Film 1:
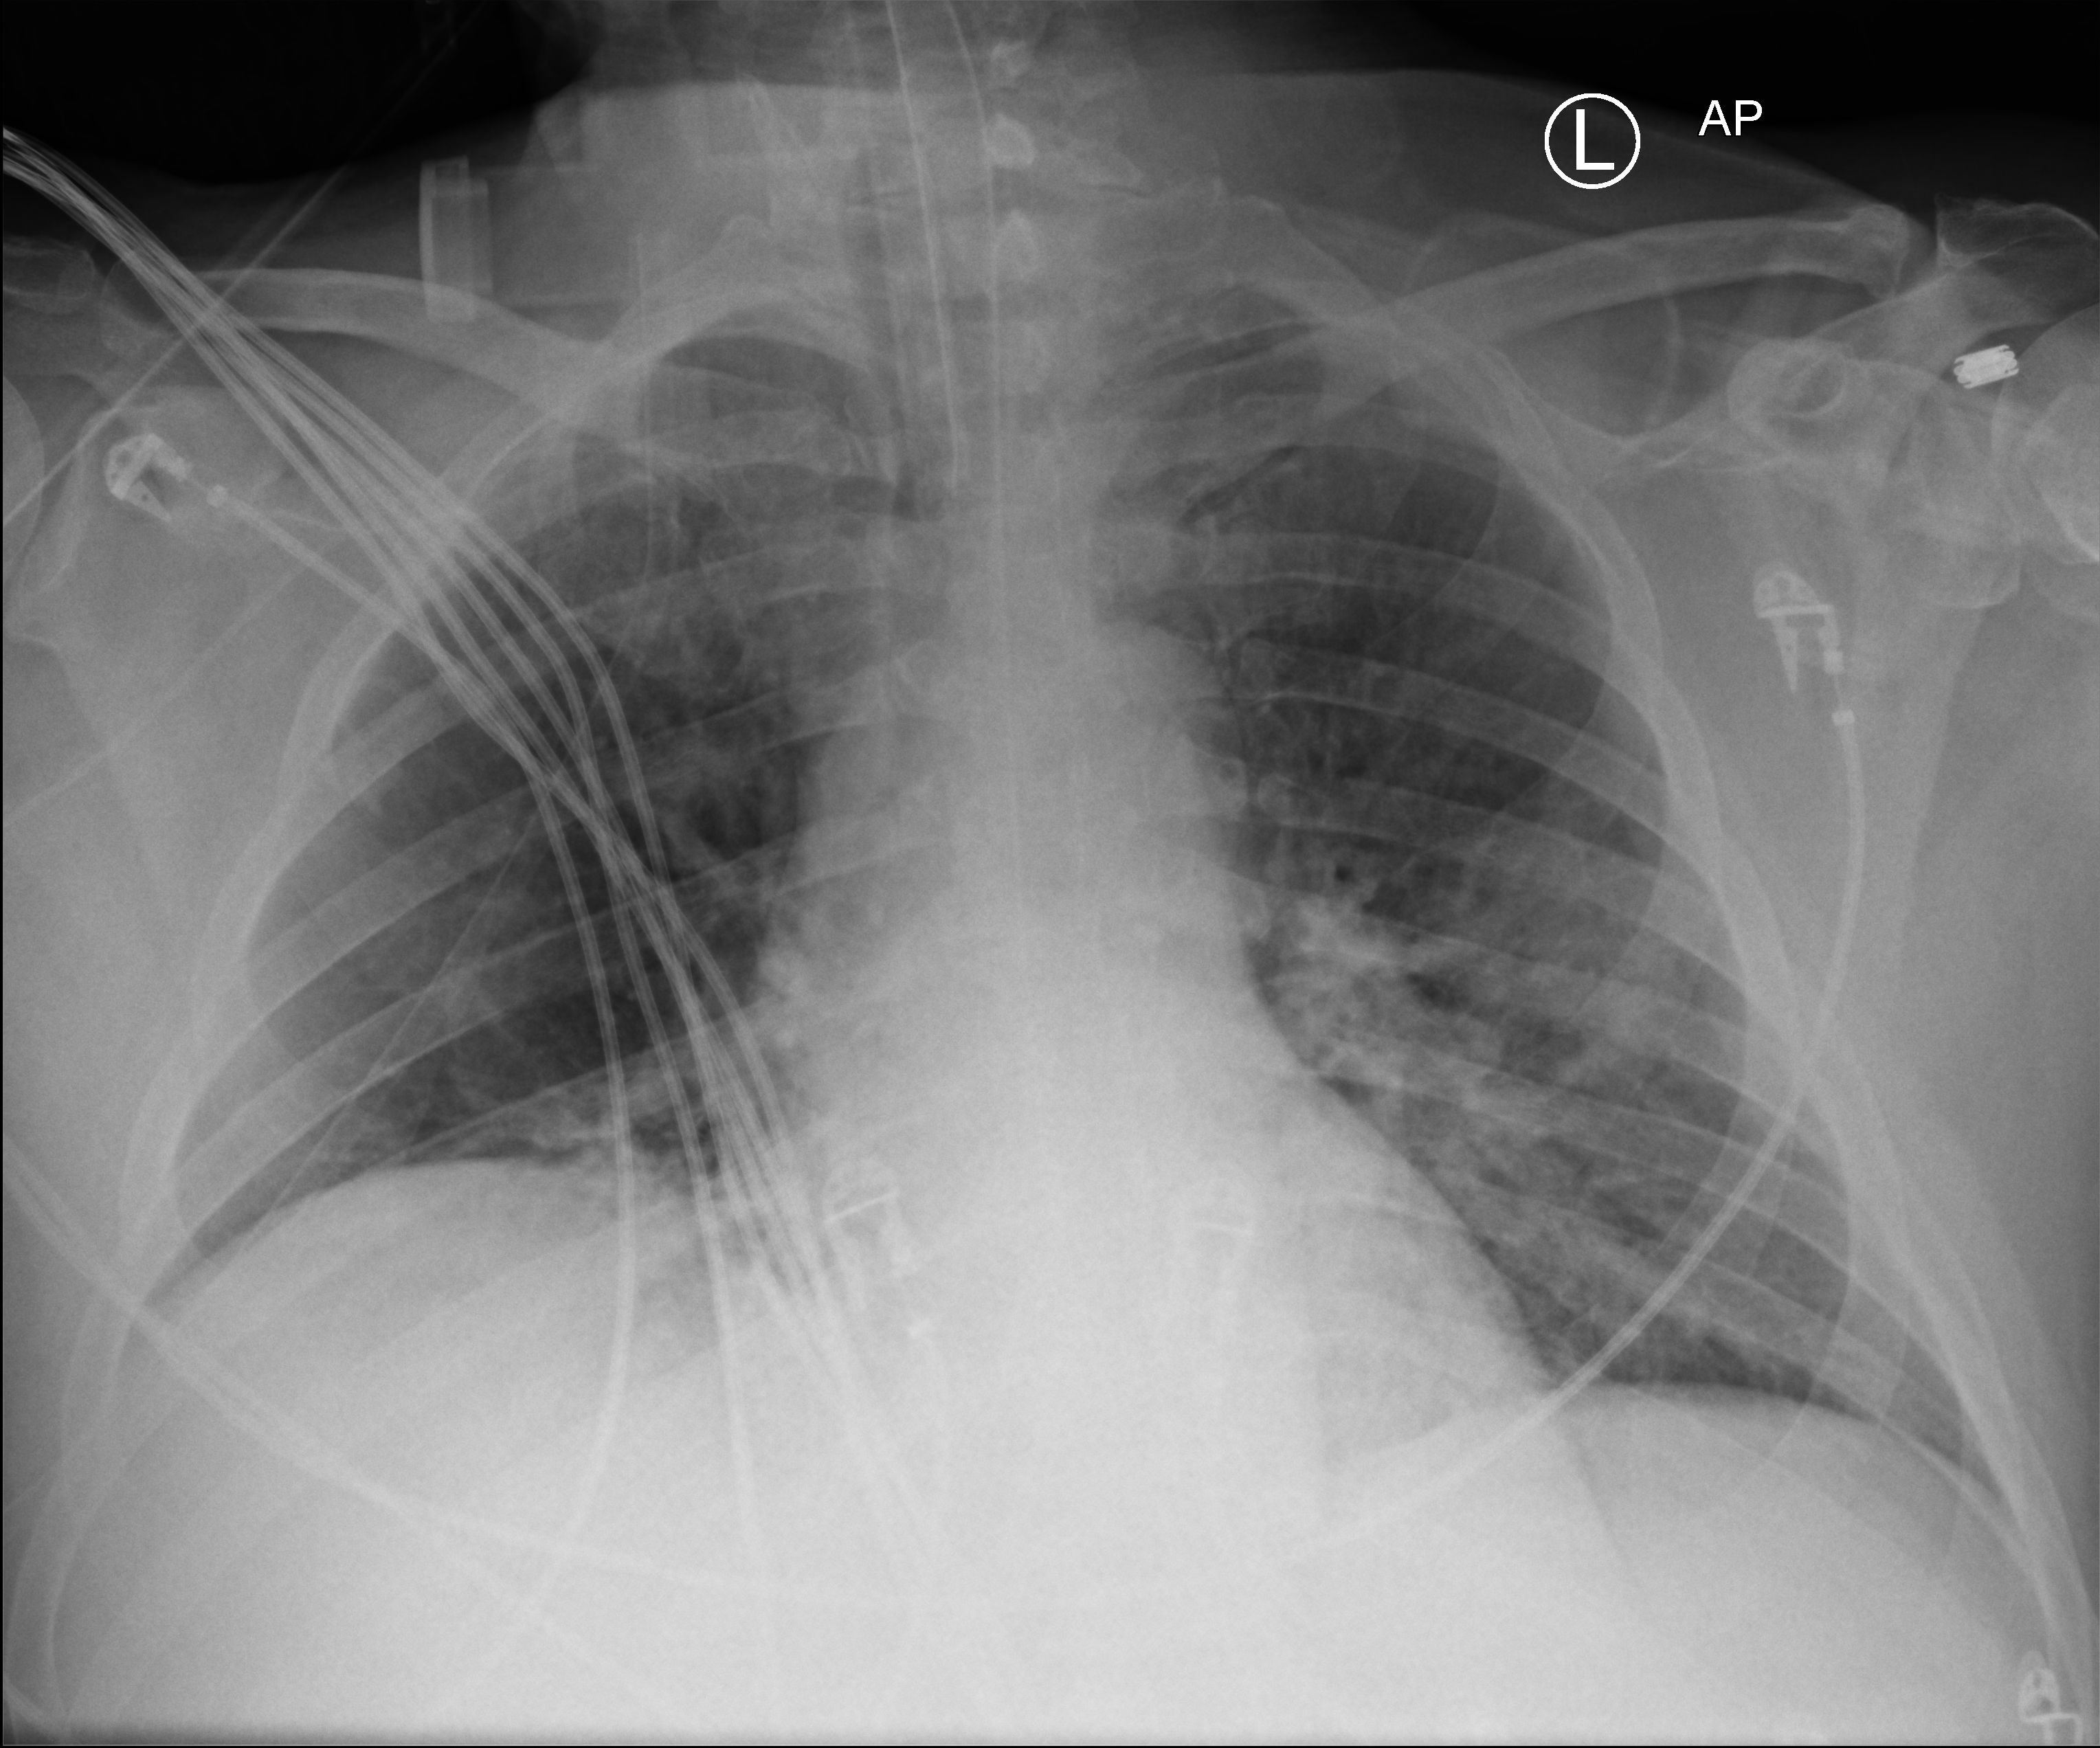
Frontal chest film.
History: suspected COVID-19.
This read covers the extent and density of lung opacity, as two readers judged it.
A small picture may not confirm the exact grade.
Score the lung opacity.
Right lung: ground-glass opacity, involving under 25%. Left lung: ground-glass opacity, involving 25–50%.
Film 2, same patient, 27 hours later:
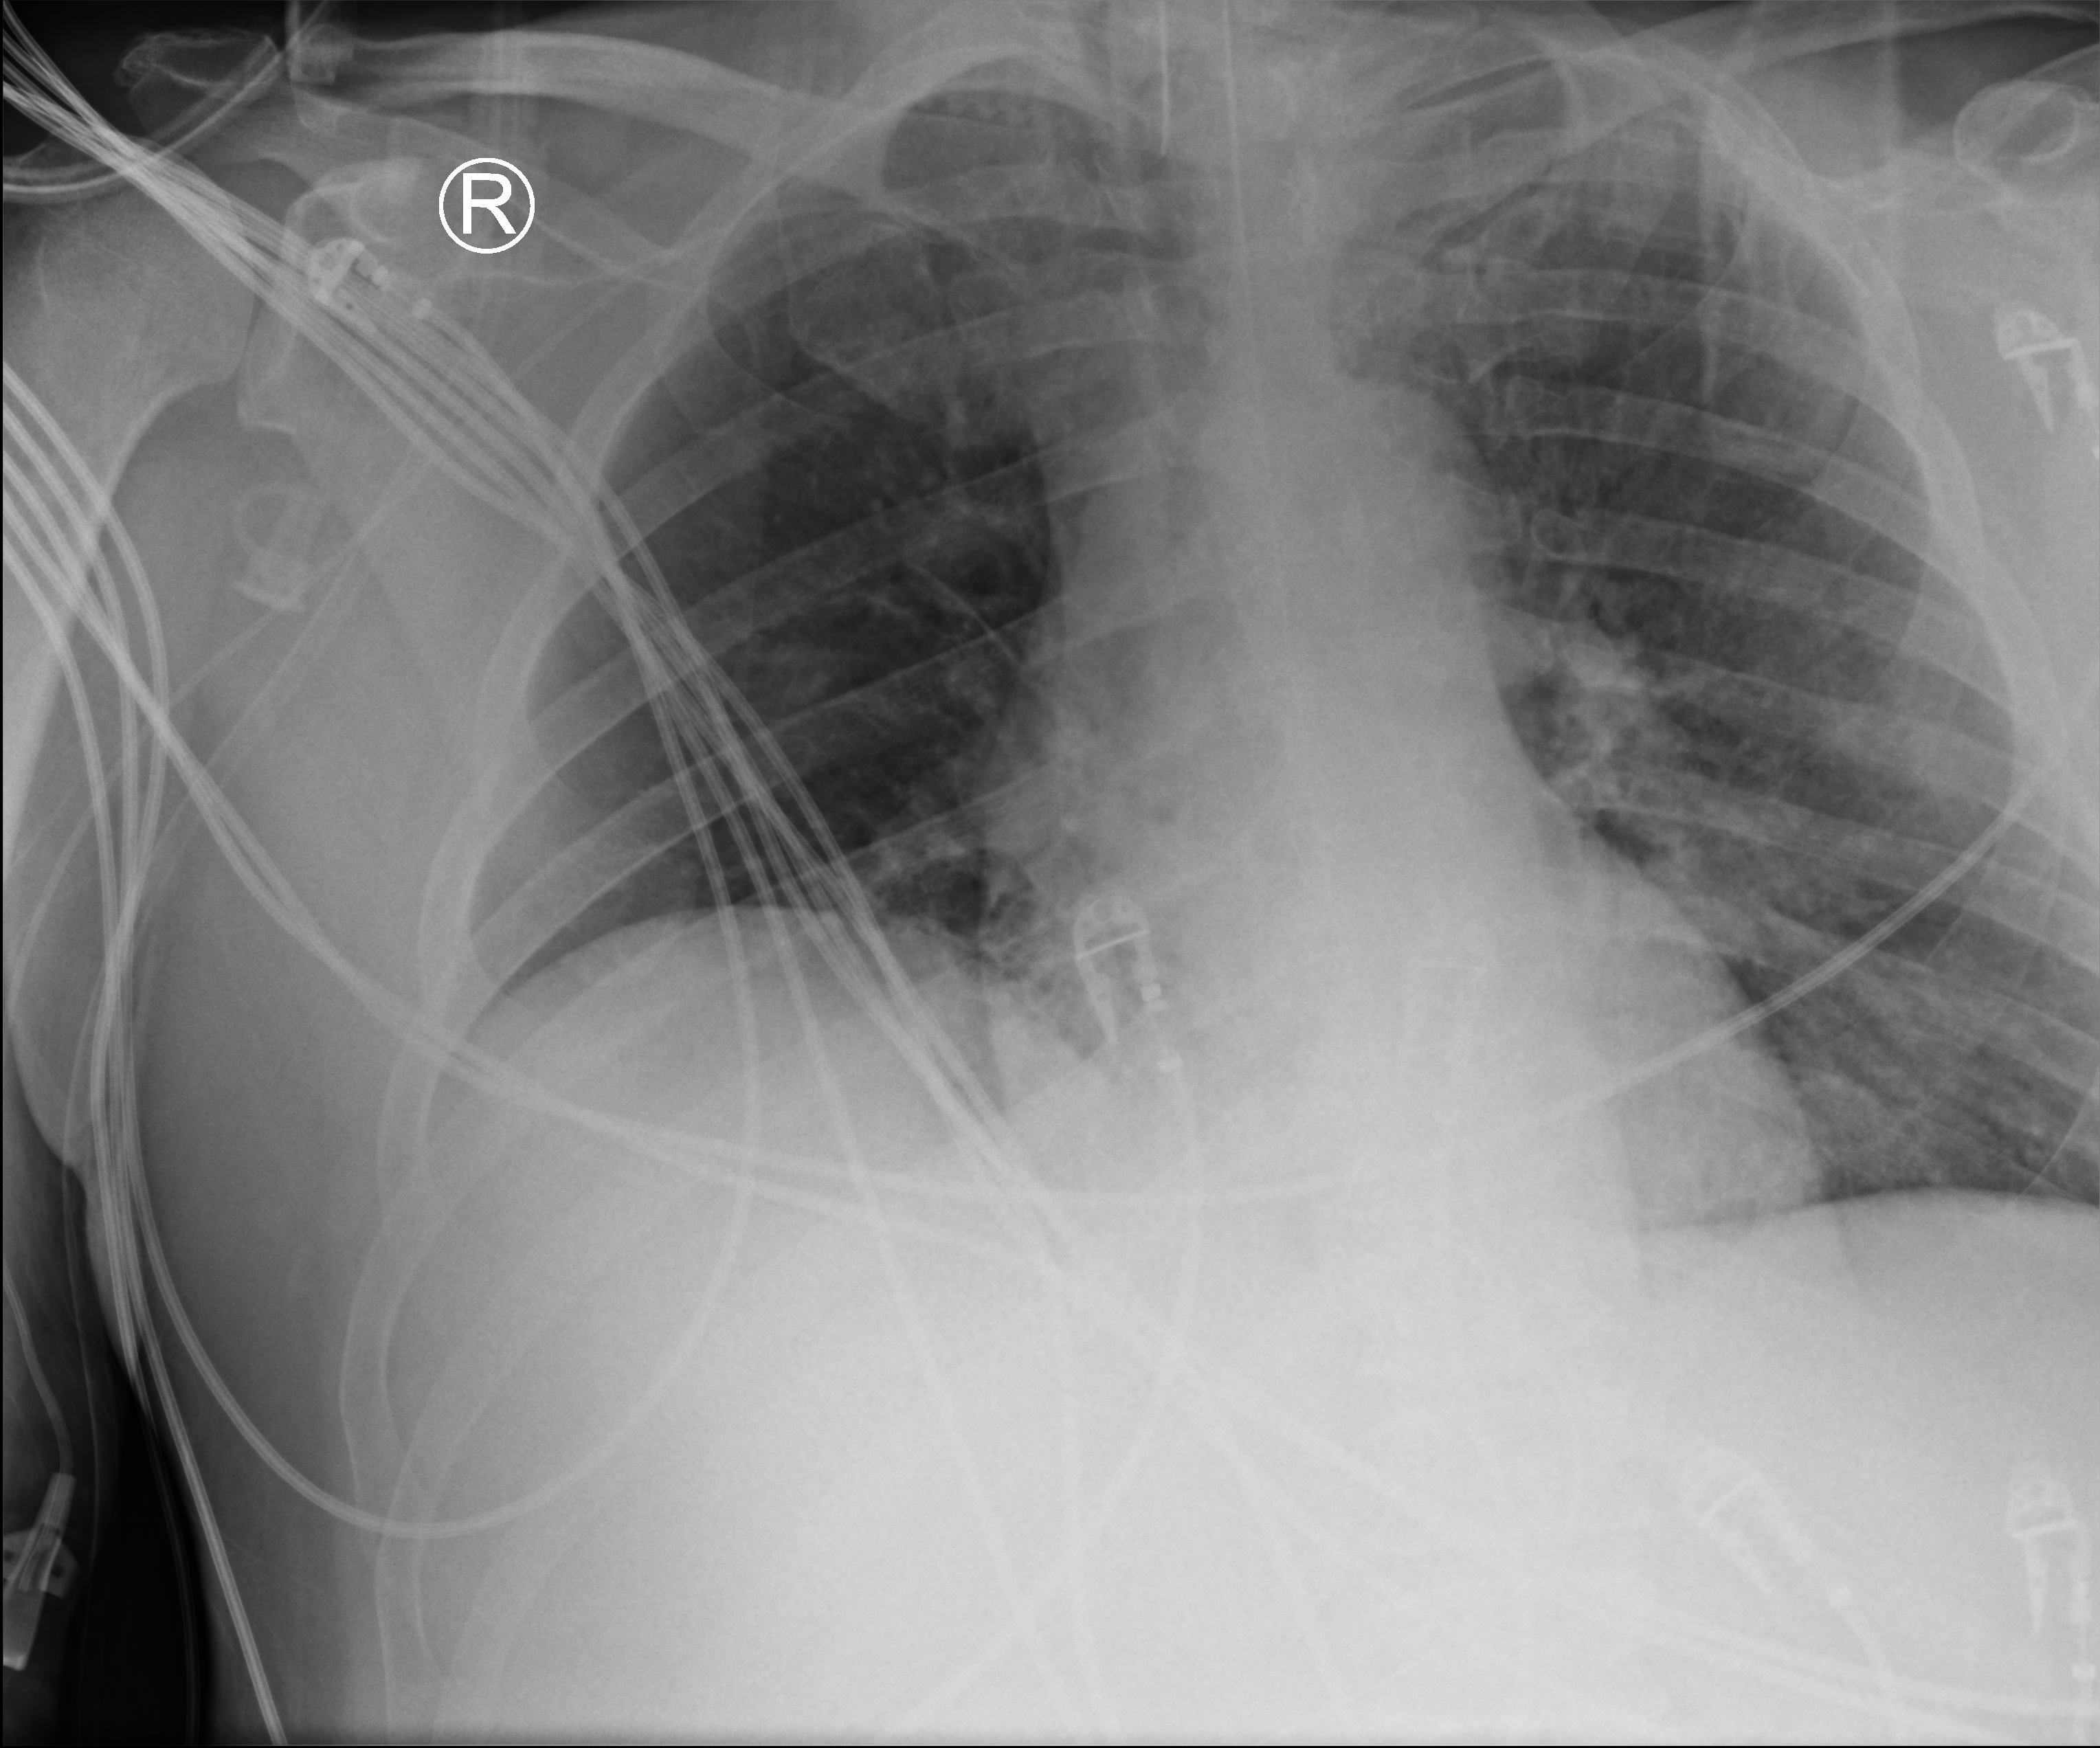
Right lung: clear. Left lung: ground-glass opacity, involving 25–50%.
From the first film to the last, mean total extent fell from 3 to 2 of 8.